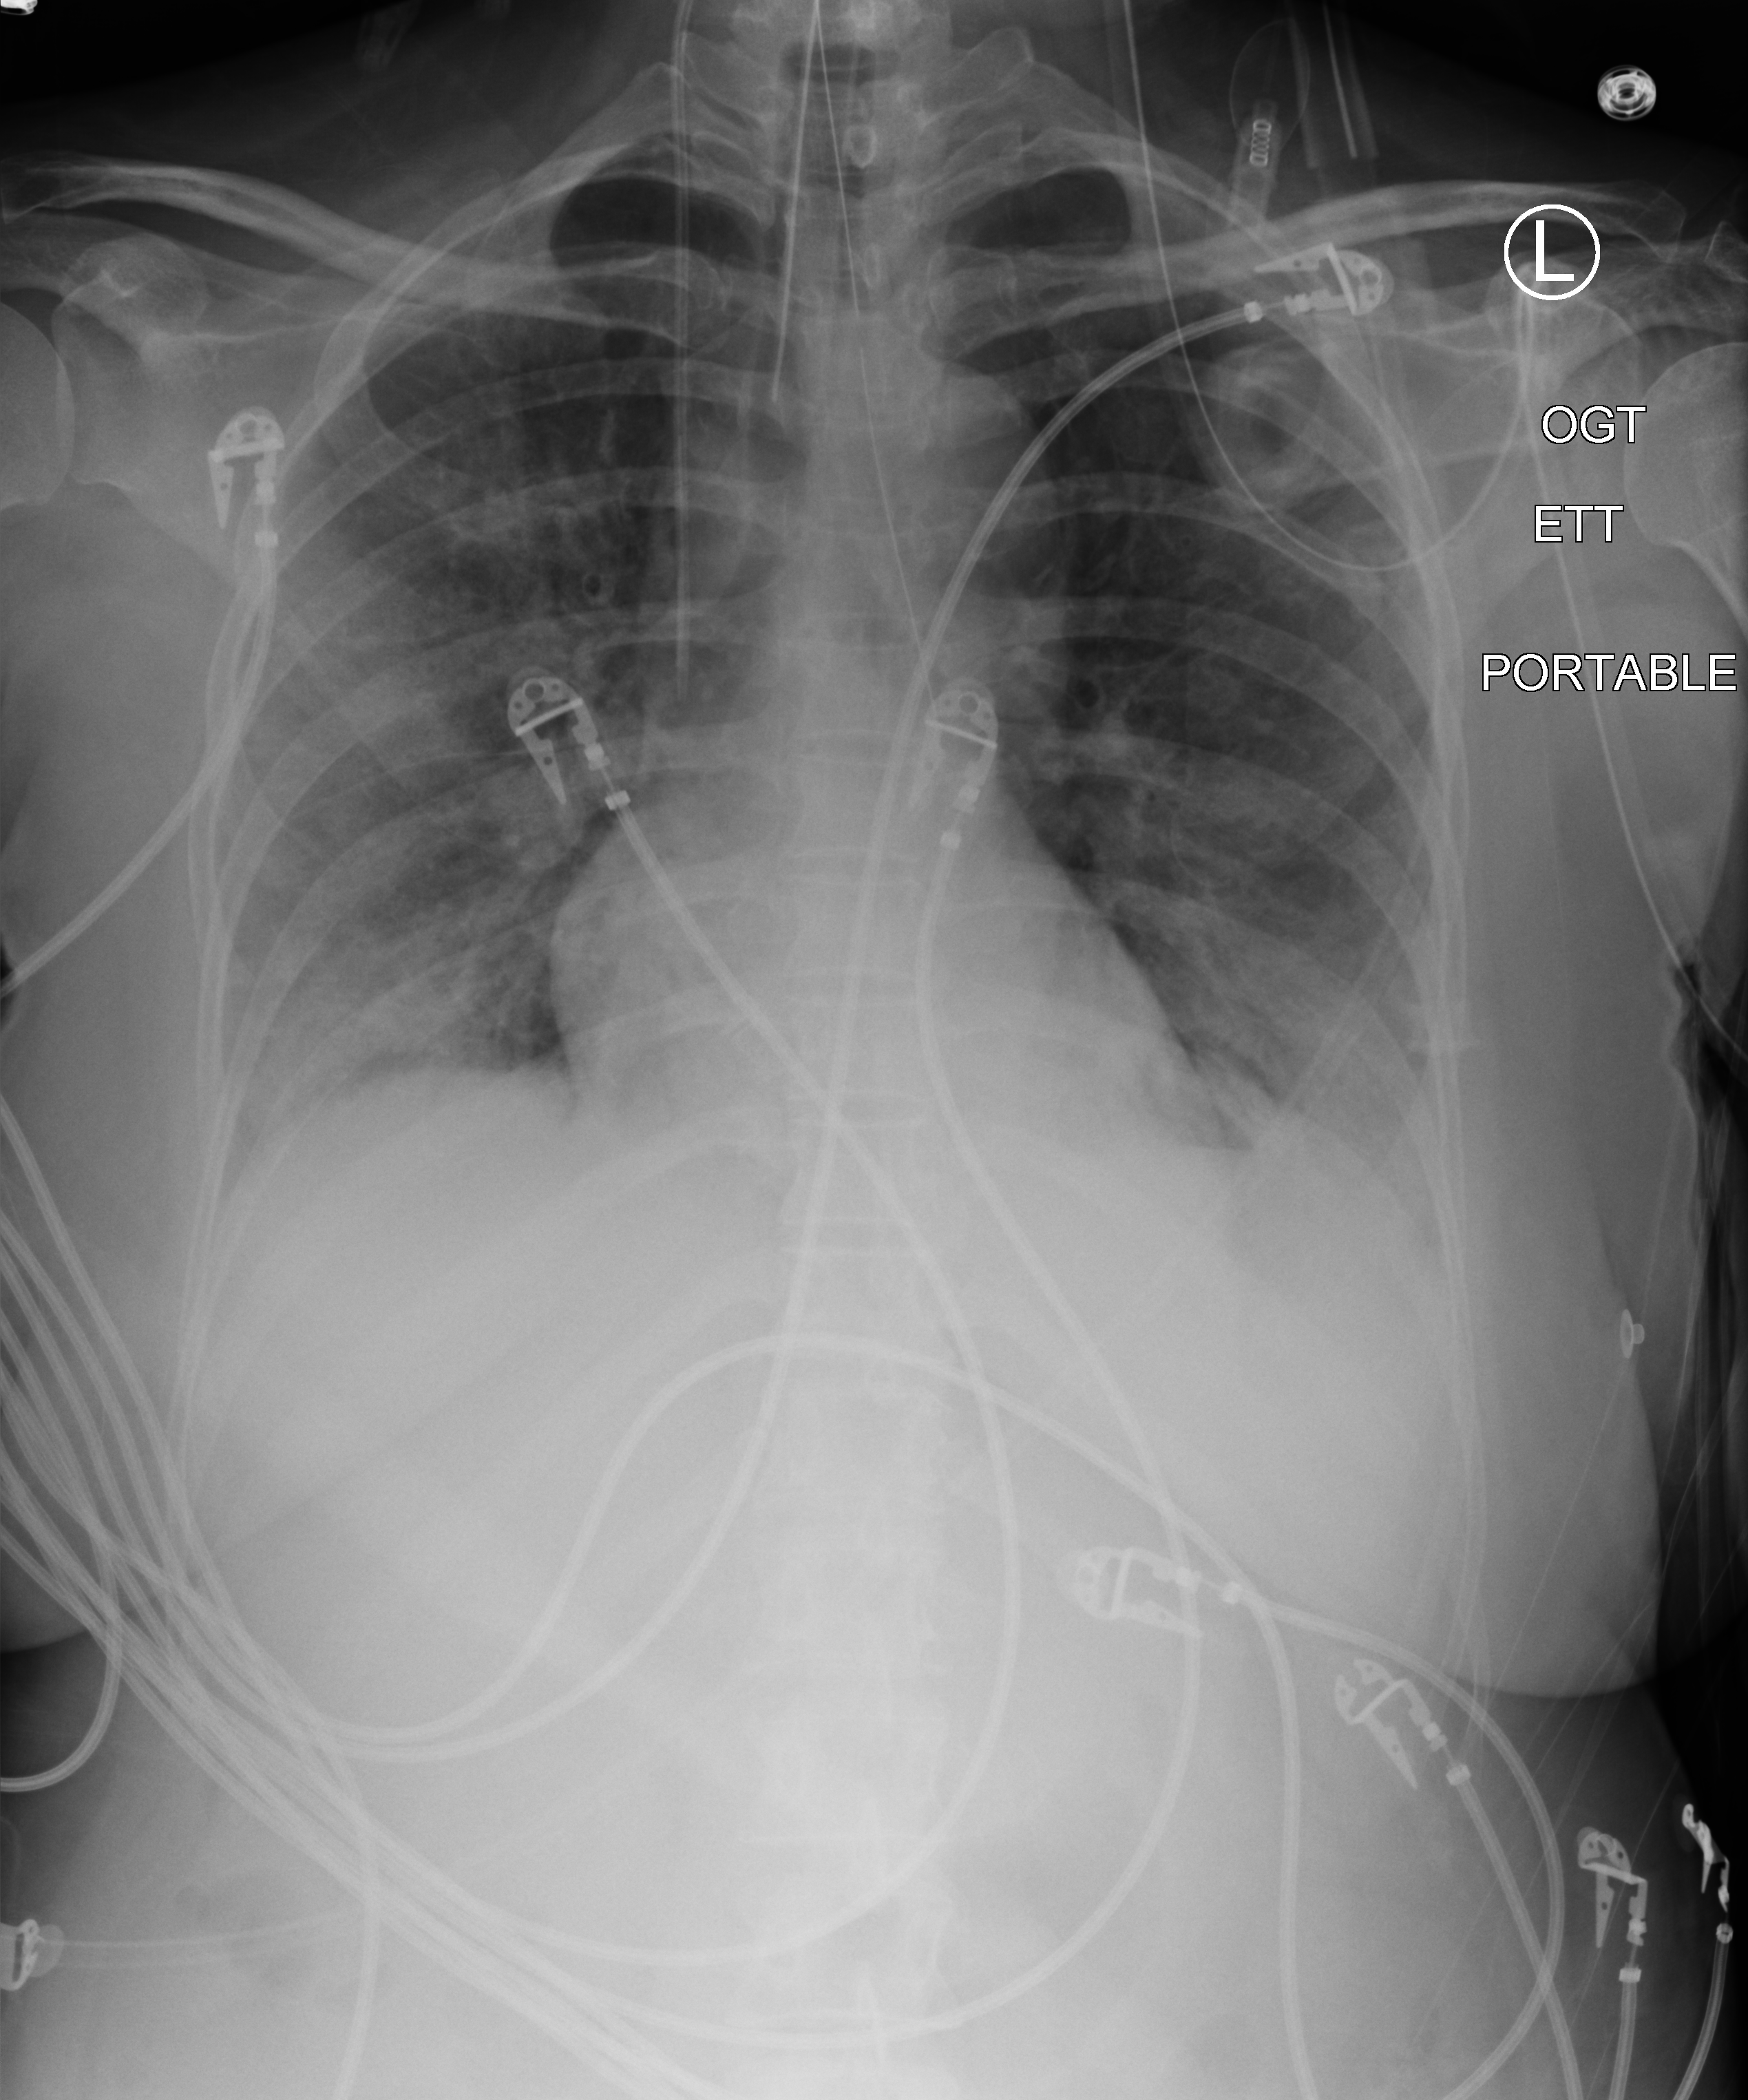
Frontal chest radiograph.
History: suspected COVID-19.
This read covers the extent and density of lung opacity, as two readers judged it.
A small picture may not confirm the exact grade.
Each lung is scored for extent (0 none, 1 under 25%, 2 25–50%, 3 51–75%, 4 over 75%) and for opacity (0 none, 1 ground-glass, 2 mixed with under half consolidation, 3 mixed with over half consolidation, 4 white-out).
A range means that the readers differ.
Right lung extent 3, opacity 2; left lung extent 2, opacity 1–2. Mean totals: extent 5 of 8, opacity 3.5 of 8.